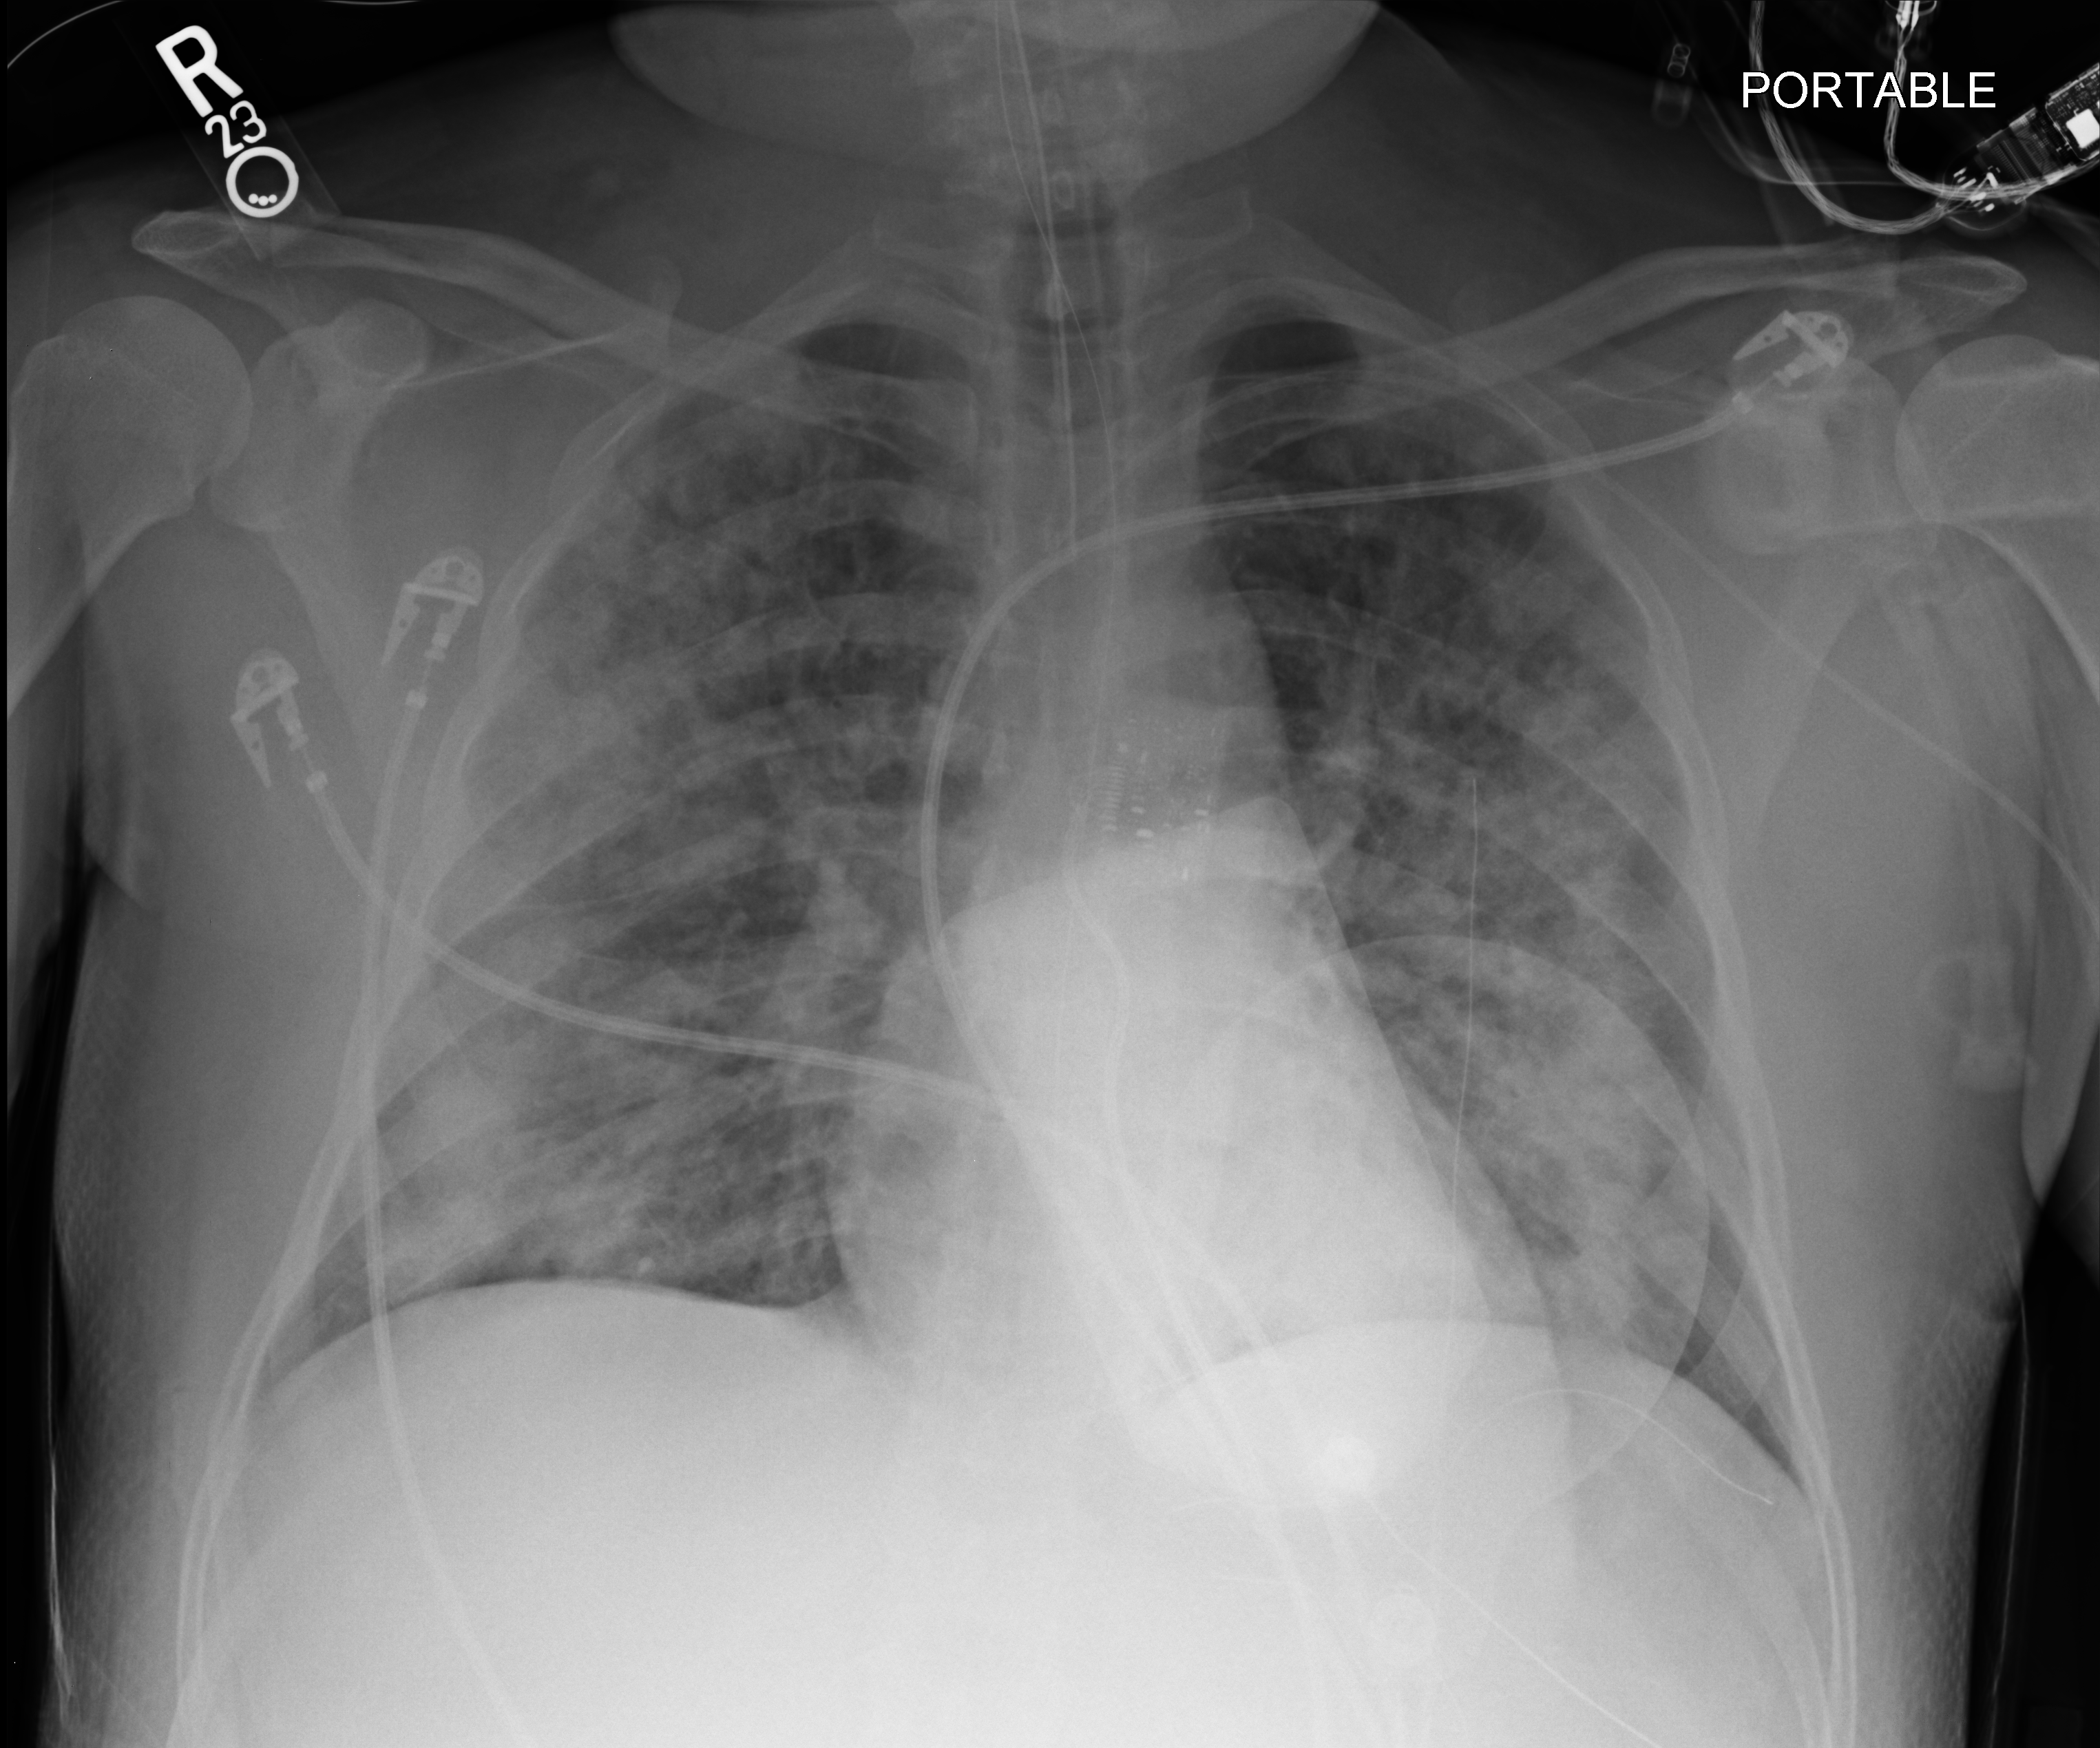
Frontal chest radiograph.
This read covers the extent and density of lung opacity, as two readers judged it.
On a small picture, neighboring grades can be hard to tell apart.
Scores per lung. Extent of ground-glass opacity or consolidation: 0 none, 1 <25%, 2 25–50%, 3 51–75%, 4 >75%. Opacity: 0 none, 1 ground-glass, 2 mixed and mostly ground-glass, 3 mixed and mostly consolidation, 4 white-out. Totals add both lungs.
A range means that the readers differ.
Right lung extent 4, opacity 3; left lung extent 3–4, opacity 3. Mean totals: extent 7.5 of 8, opacity 6 of 8.